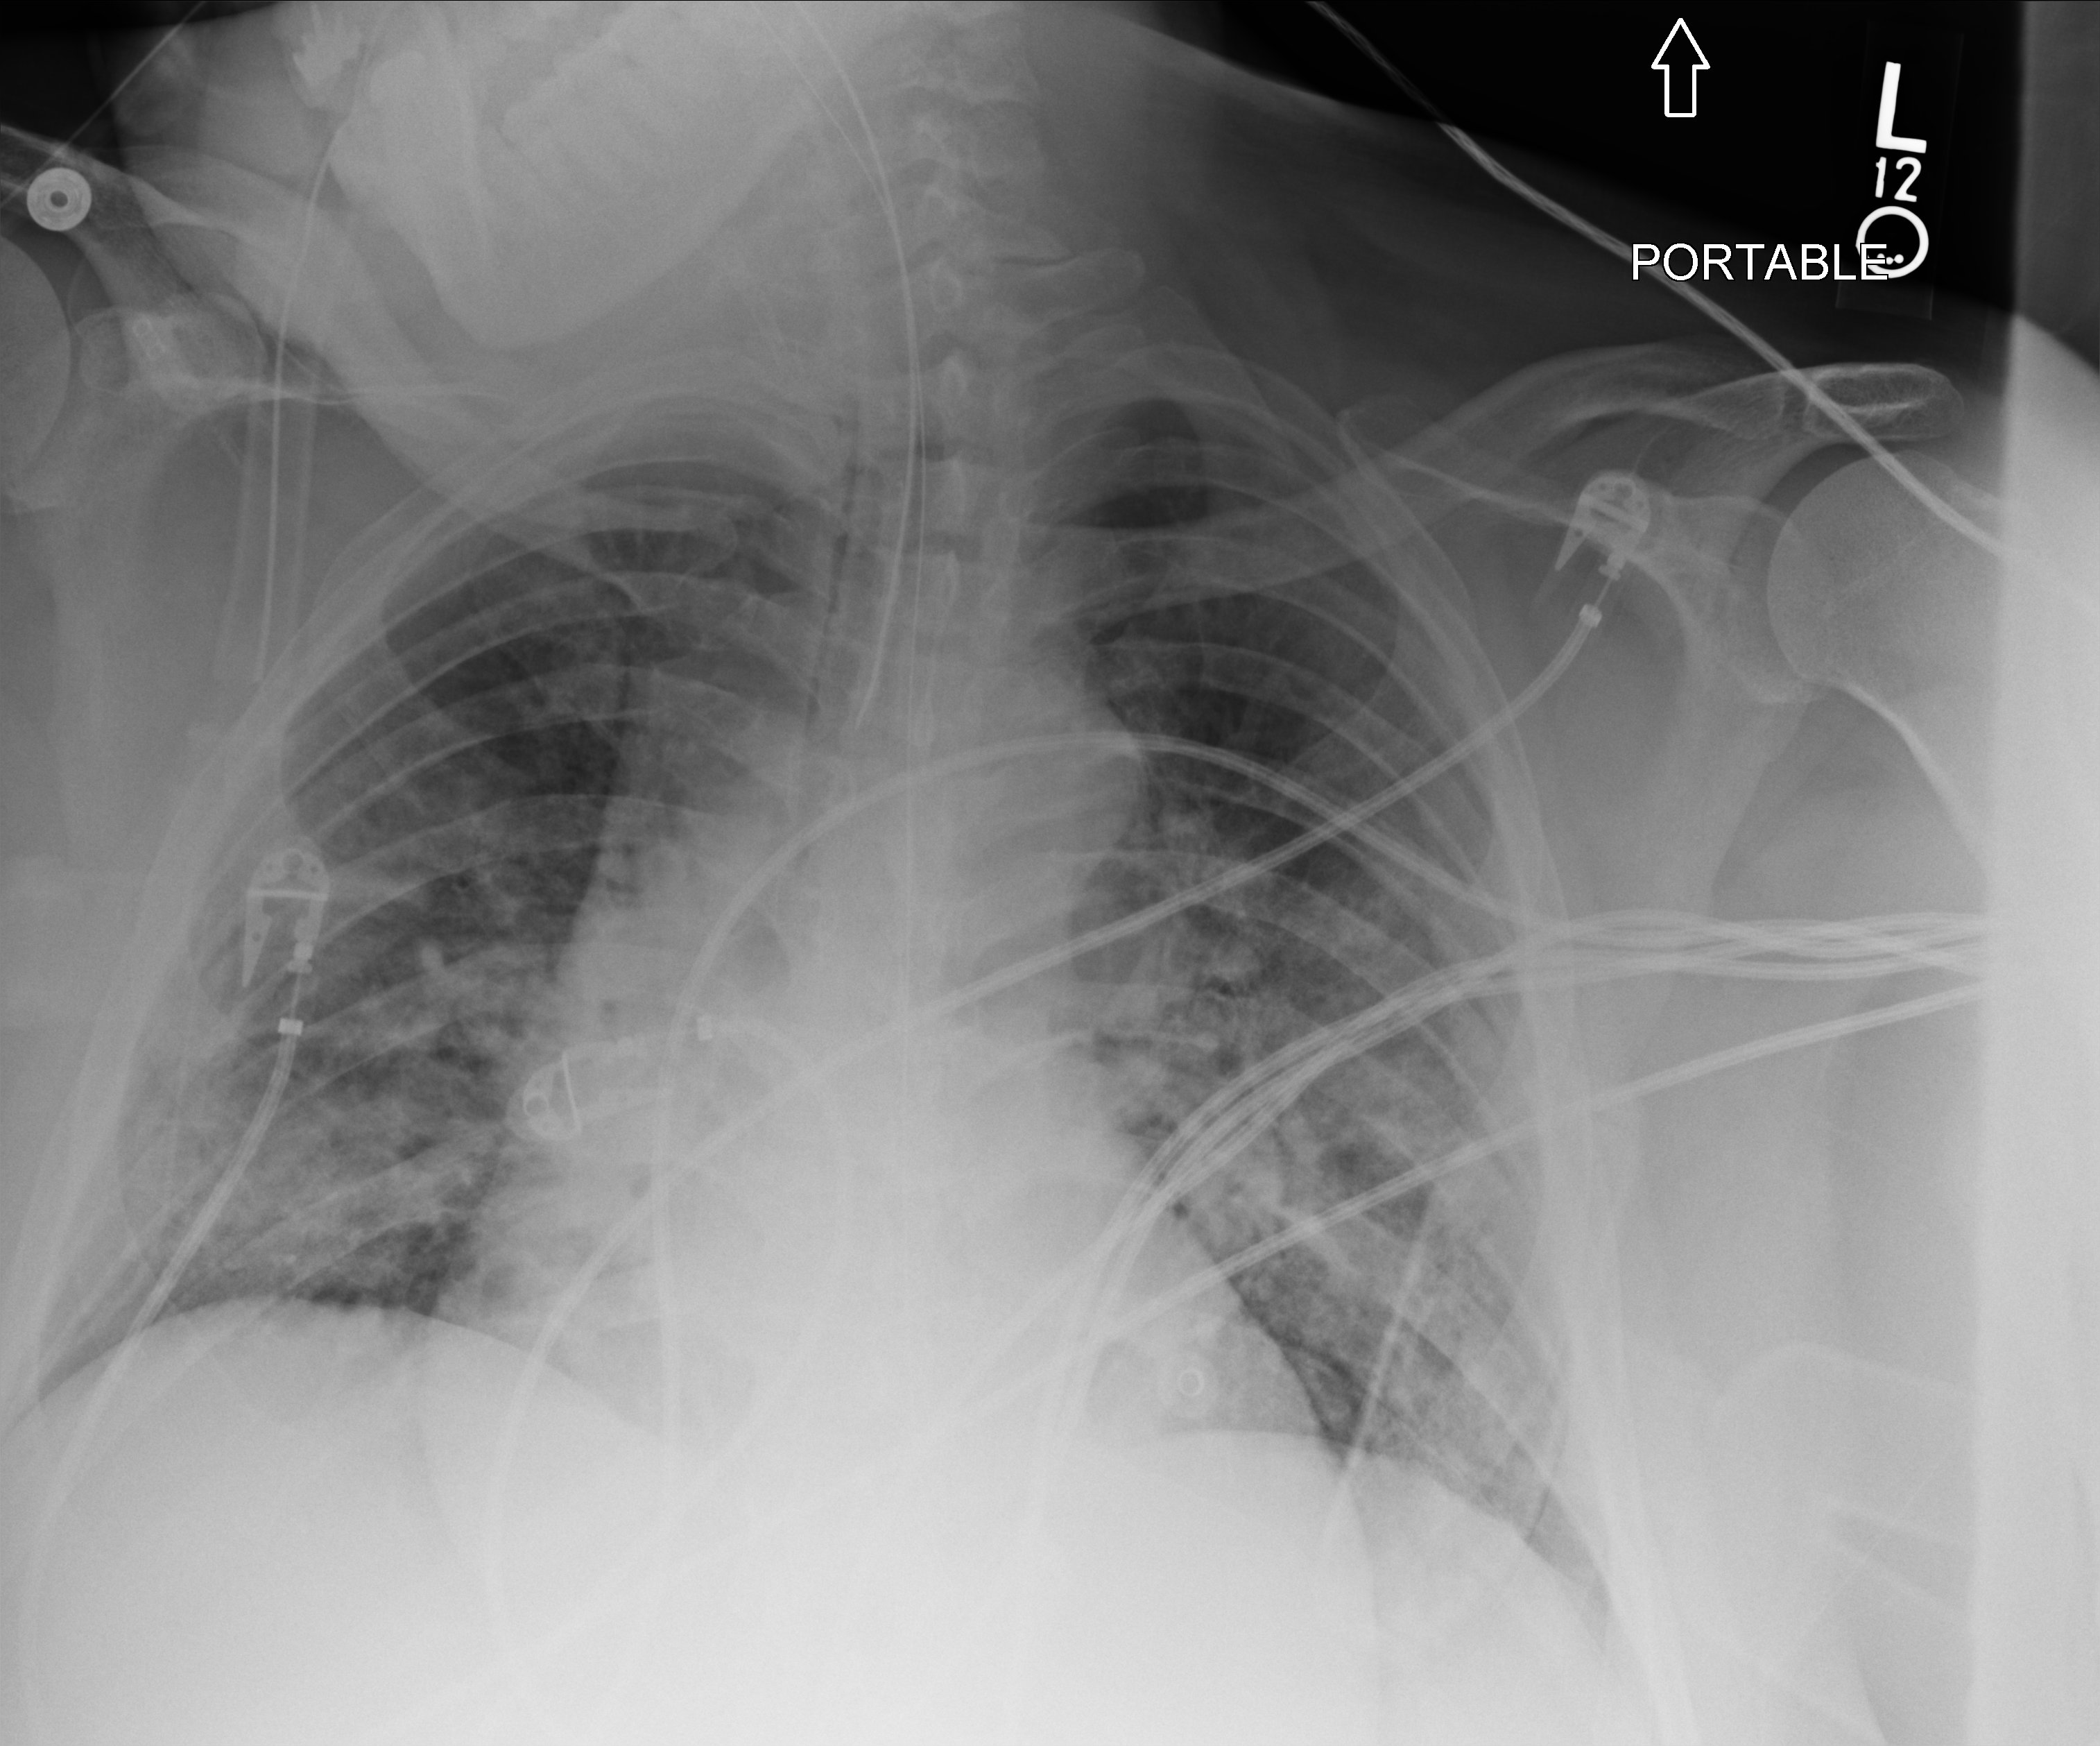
Chest X-ray, frontal view.
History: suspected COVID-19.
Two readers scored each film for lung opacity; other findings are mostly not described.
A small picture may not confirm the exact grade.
Right lung: mixed opacity, mostly ground-glass, involving 51–100% (readers differ). Left lung: mixed opacity, mostly ground-glass, involving 51–75%.